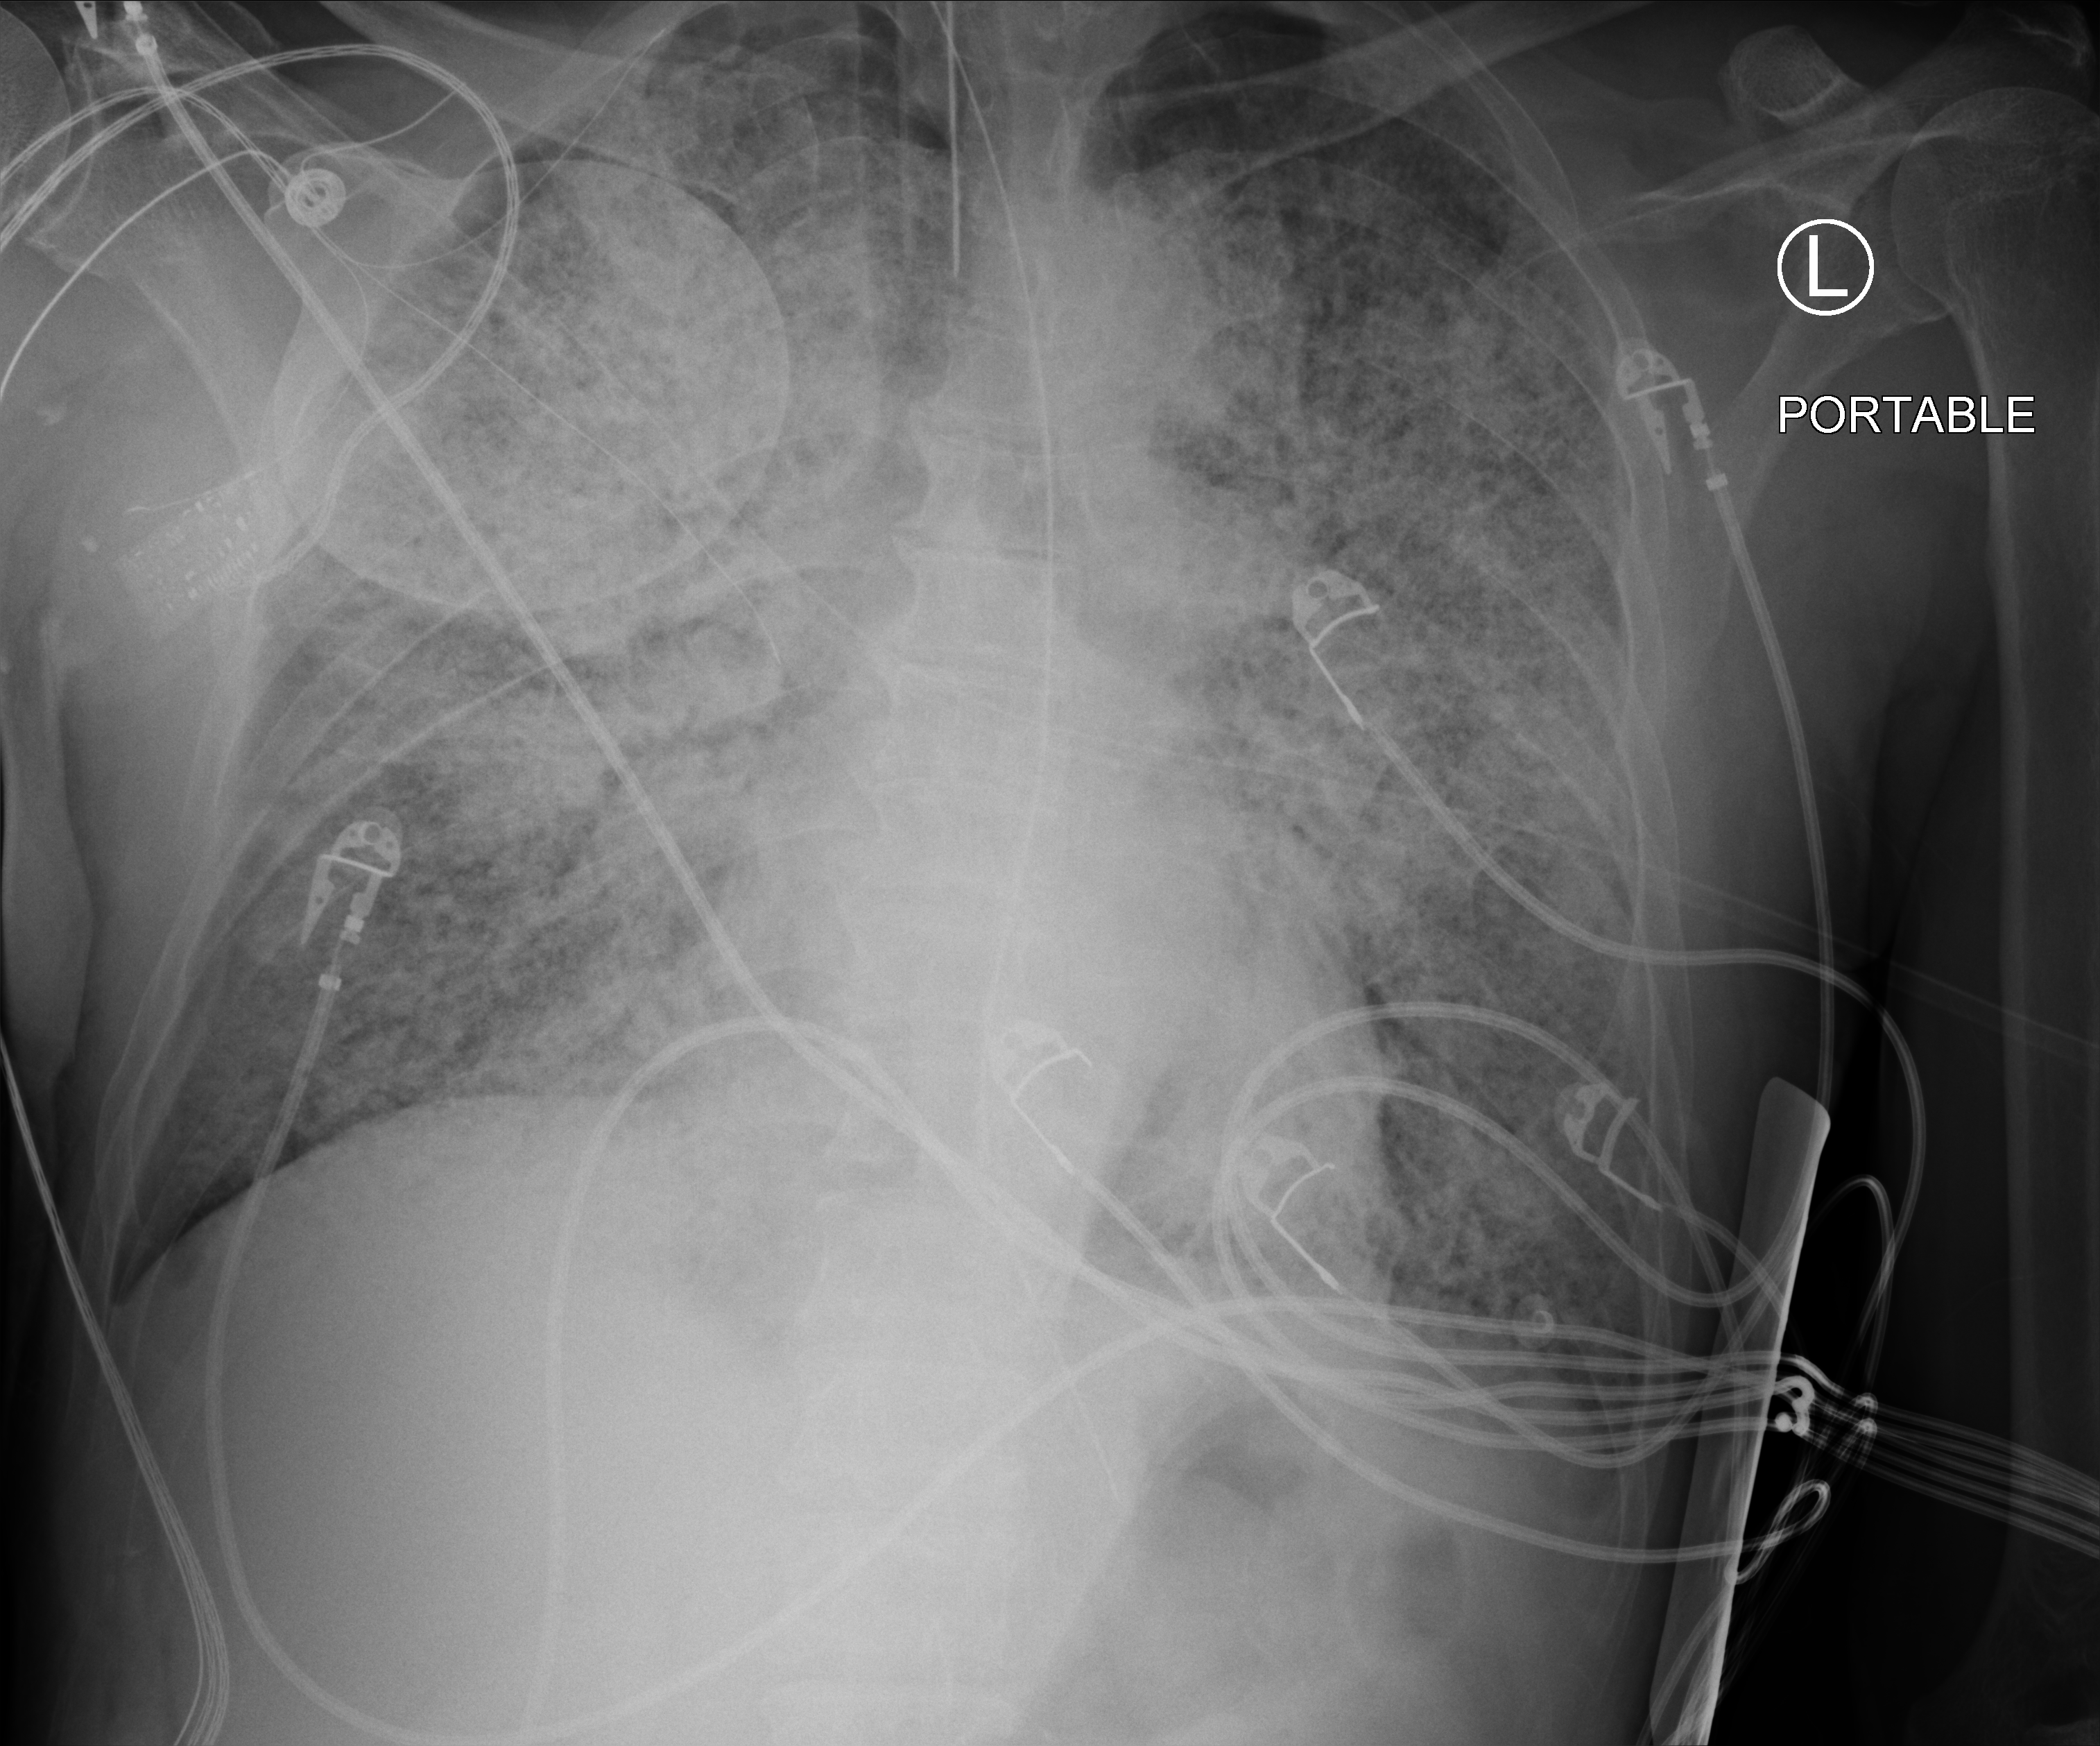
Frontal chest film.
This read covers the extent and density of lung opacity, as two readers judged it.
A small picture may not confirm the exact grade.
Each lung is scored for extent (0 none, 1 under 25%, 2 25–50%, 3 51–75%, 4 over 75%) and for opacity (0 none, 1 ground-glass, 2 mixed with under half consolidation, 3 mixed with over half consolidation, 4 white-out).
{"reads": [{"right_extent": 4, "right_opacity": 4, "left_extent": 4, "left_opacity": 3}, {"right_extent": 4, "right_opacity": 4, "left_extent": 4, "left_opacity": 3}]}